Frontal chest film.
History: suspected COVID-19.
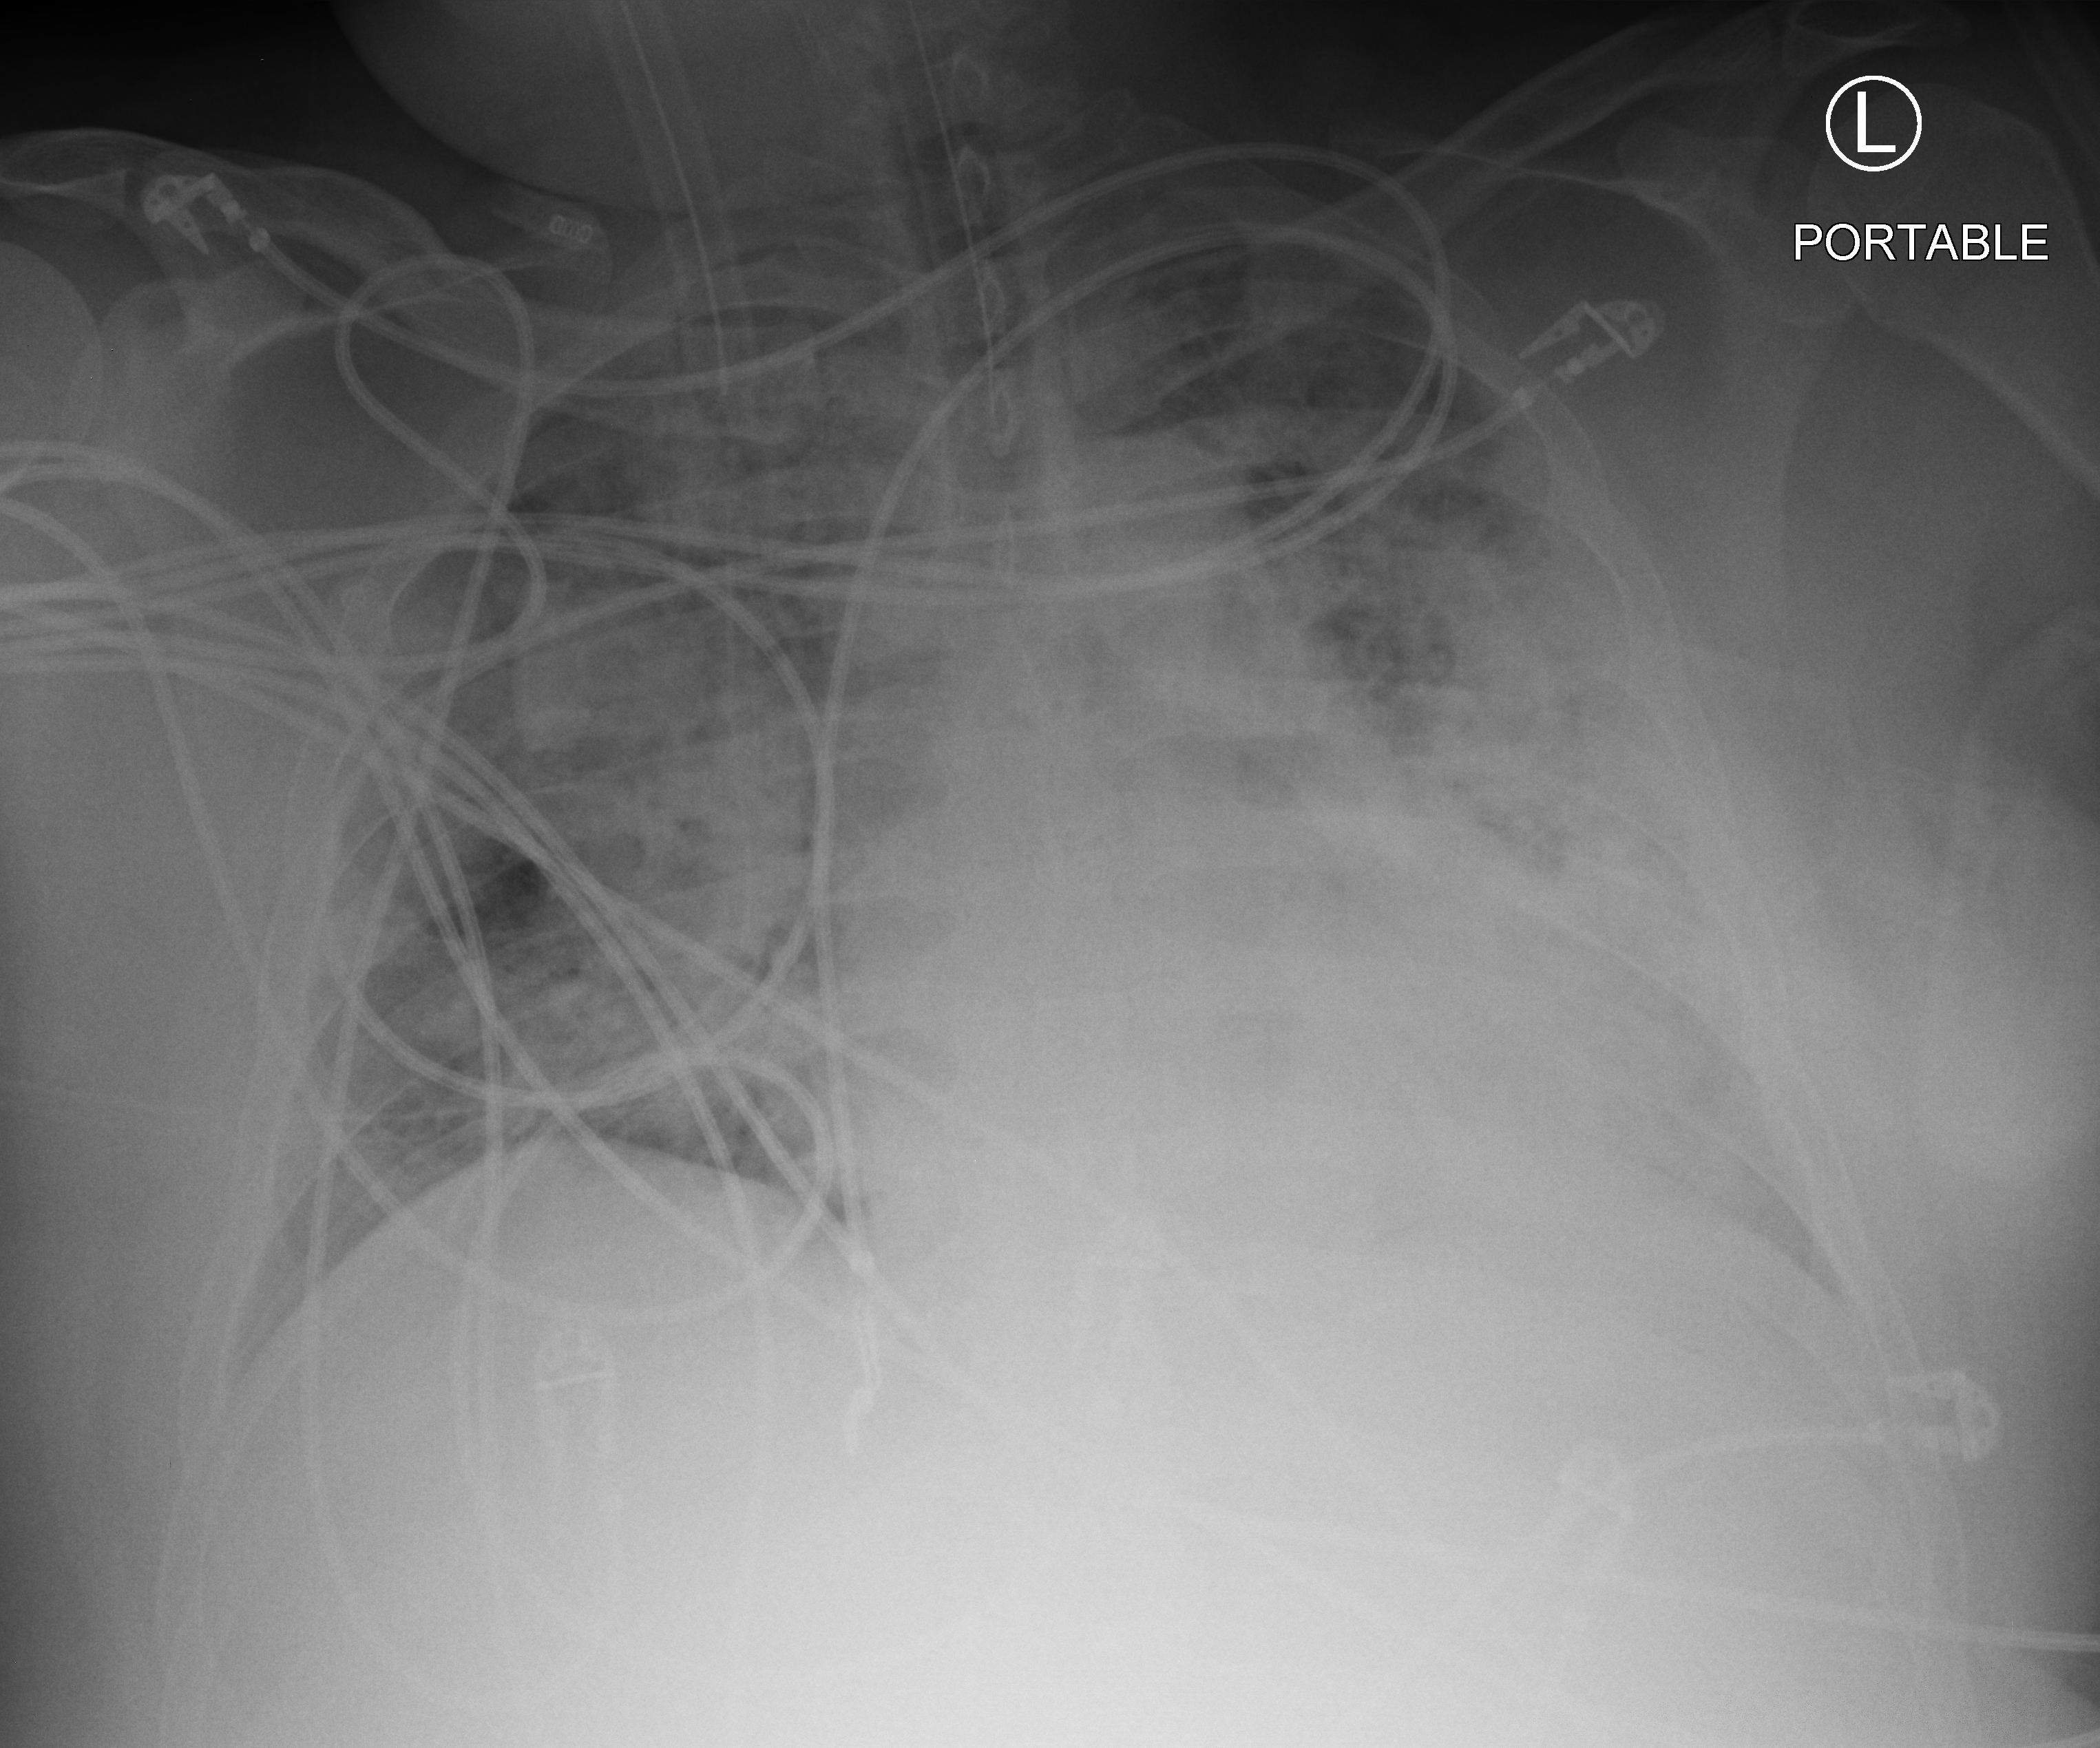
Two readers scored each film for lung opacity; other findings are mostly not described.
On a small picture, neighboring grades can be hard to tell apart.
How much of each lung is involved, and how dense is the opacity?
Right lung: mixed opacity, mostly consolidation, involving over 75%. Left lung: the densest grade of opacity (grade 4, white-out), involving over 75%.